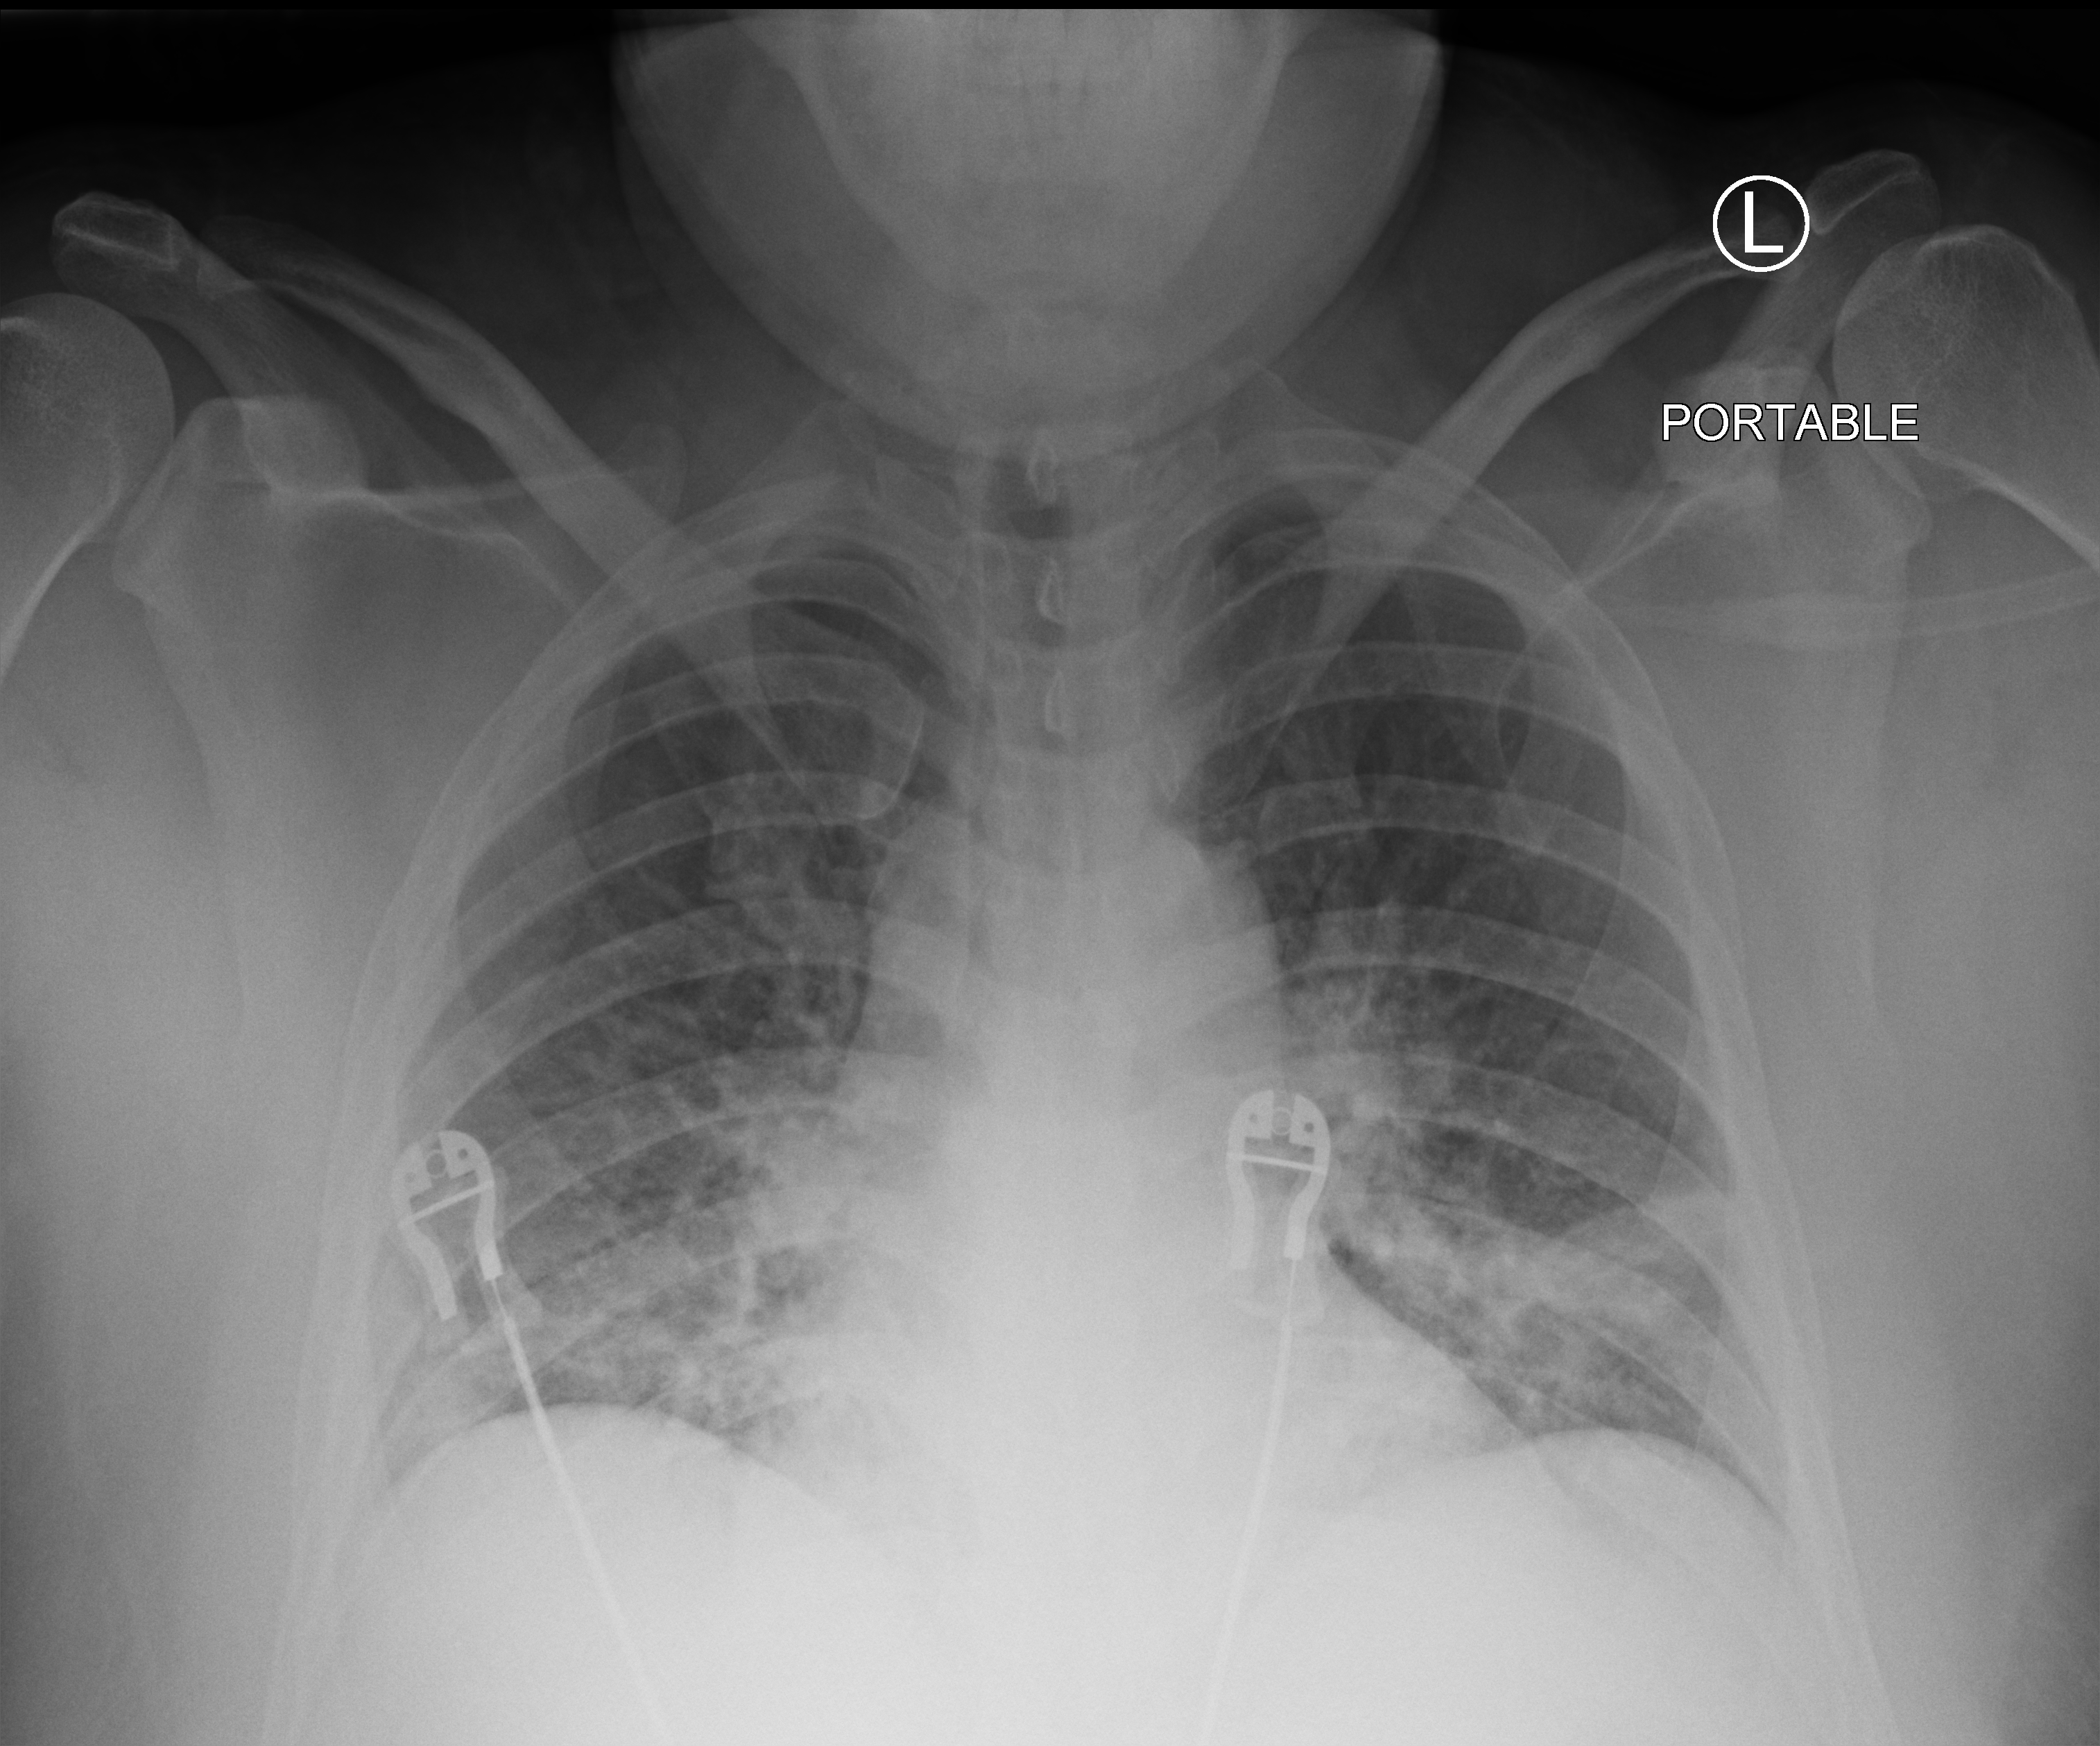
Frontal chest radiograph.
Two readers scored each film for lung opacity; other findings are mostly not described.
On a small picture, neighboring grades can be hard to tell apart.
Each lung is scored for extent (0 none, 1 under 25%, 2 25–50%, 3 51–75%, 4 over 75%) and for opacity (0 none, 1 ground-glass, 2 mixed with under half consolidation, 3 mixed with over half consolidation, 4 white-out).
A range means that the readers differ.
Right lung extent 2–3, opacity 2; left lung extent 2–3, opacity 2. Mean totals: extent 5 of 8, opacity 4 of 8.